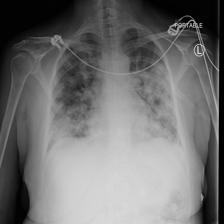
Frontal chest film.
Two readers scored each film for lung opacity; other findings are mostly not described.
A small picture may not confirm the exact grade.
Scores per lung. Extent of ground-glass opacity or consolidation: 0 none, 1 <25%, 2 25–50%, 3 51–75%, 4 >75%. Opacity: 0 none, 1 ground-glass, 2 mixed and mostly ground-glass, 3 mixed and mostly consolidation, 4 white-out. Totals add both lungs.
Reader 1: extent right 3, left 3 (total 6); opacity right 3, left 3 (total 6).
Reader 2: extent right 3, left 3 (total 6); opacity right 4, left 4 (total 8).